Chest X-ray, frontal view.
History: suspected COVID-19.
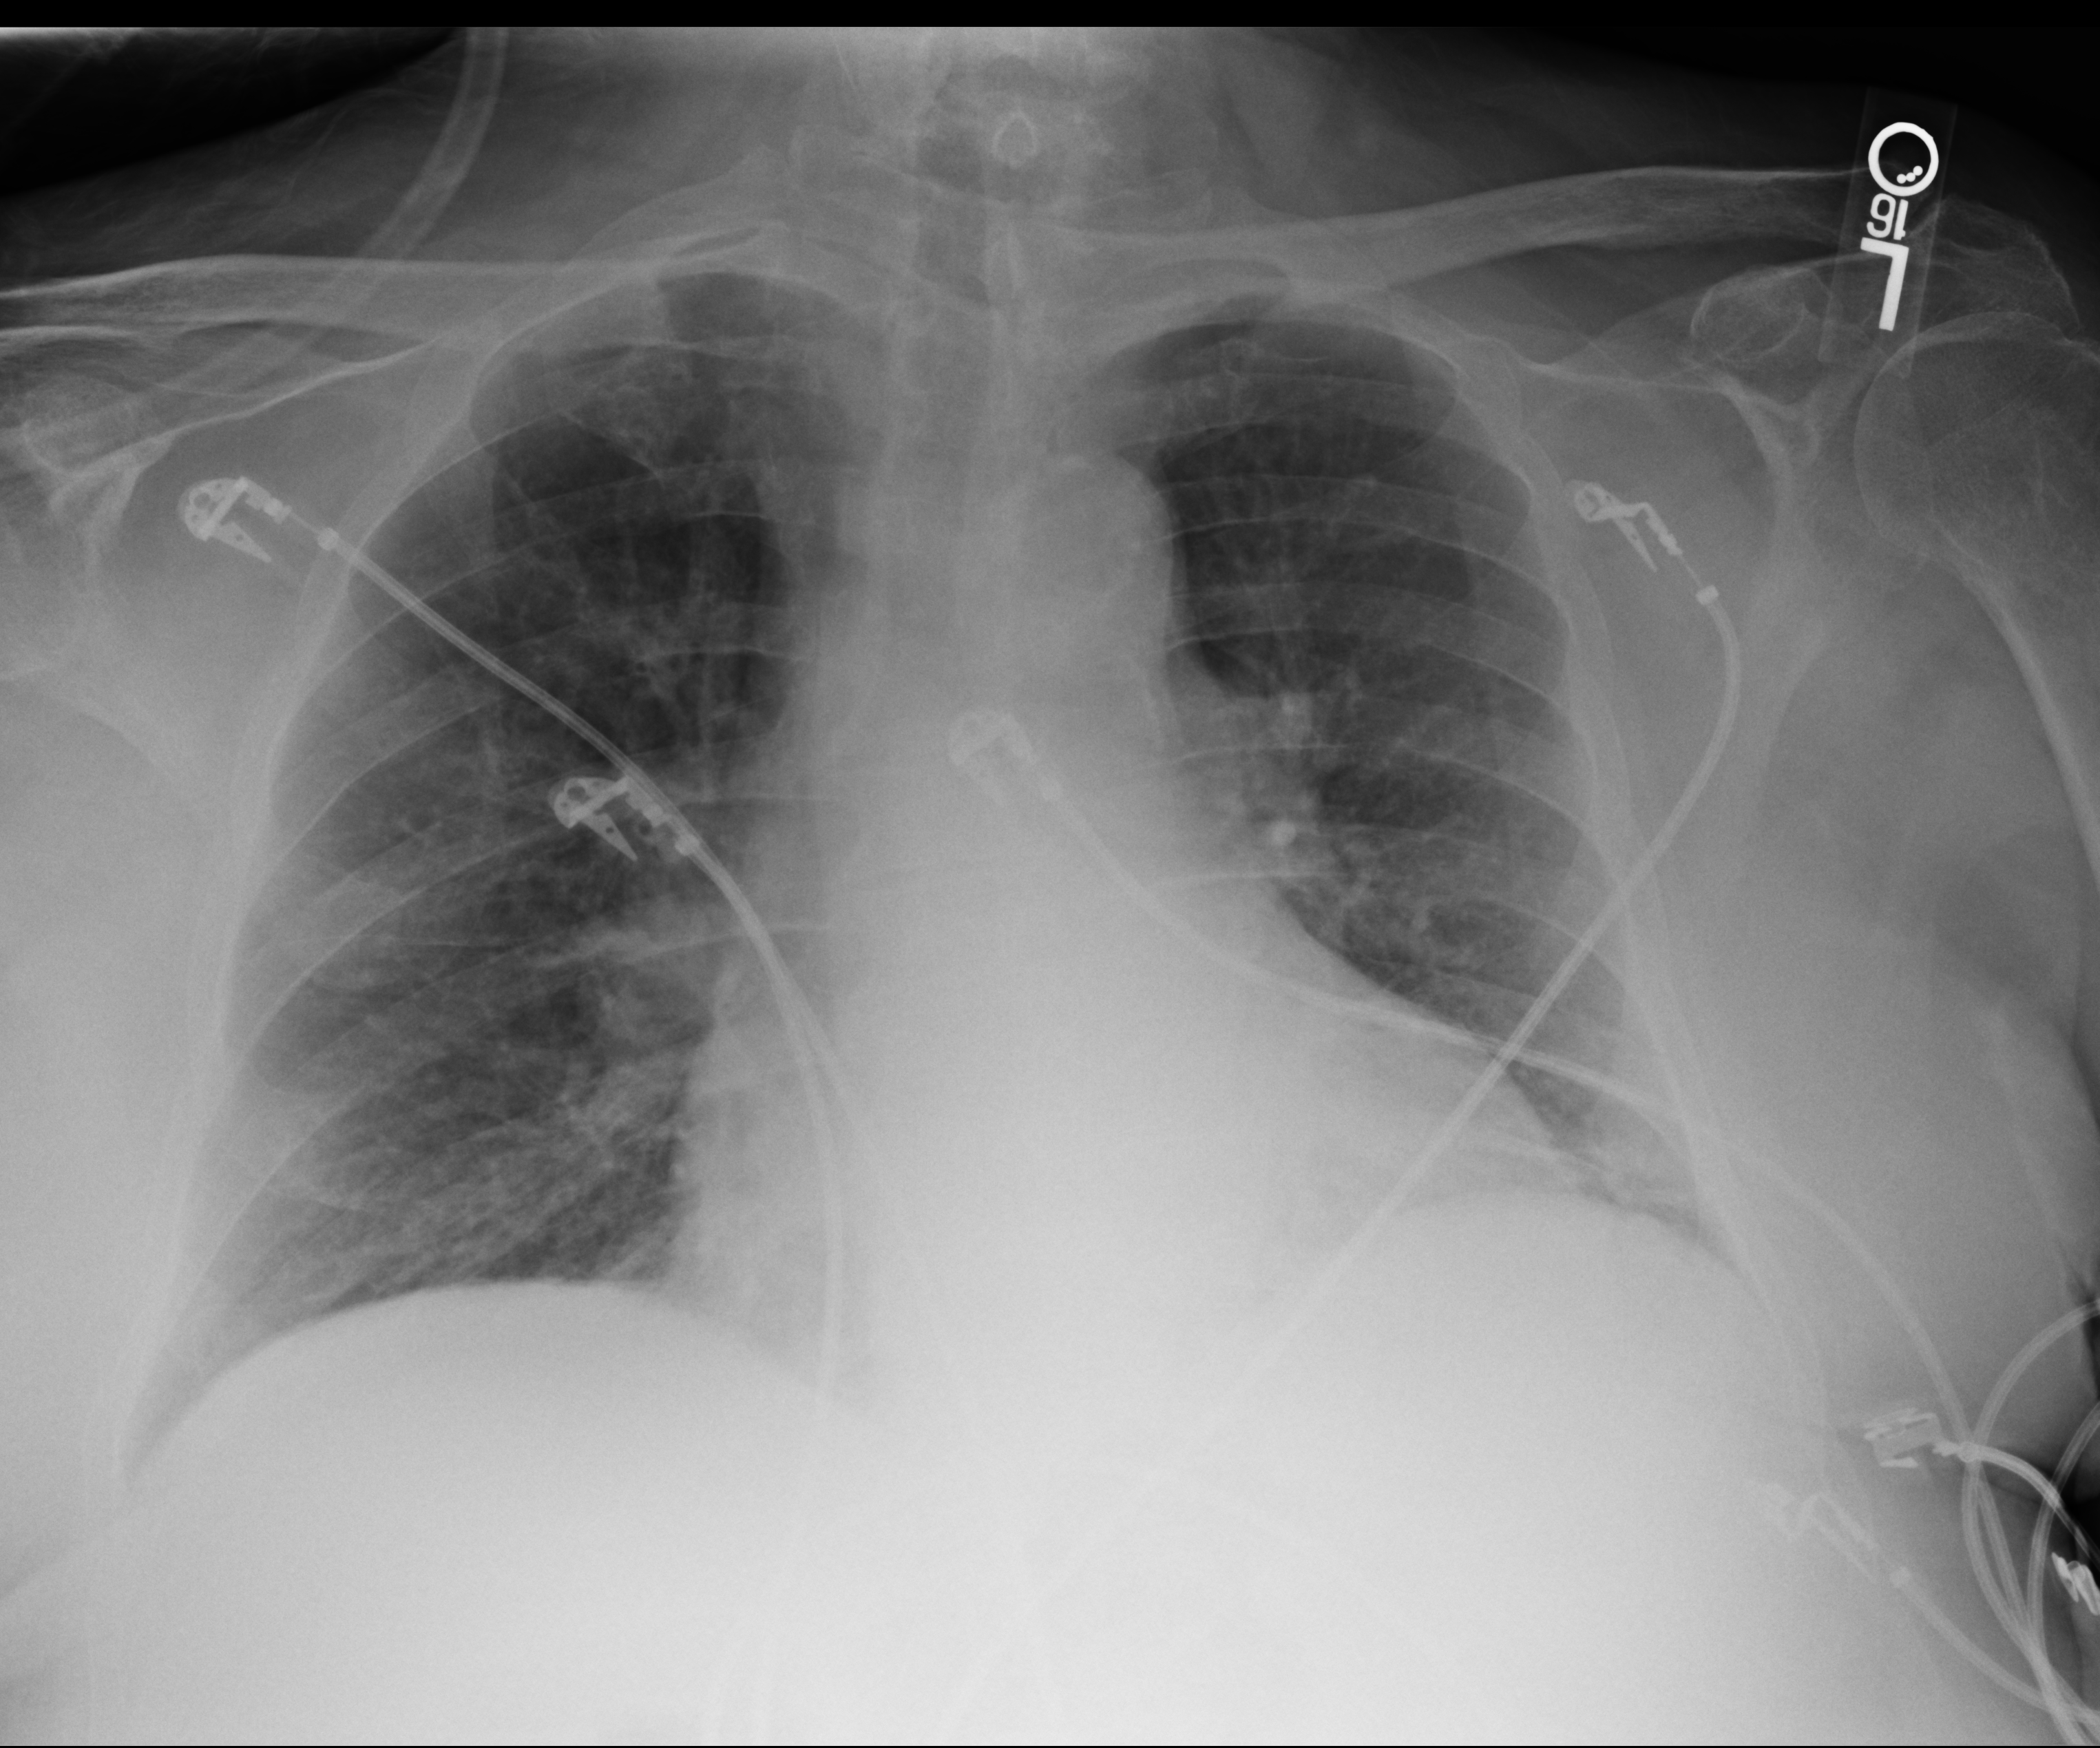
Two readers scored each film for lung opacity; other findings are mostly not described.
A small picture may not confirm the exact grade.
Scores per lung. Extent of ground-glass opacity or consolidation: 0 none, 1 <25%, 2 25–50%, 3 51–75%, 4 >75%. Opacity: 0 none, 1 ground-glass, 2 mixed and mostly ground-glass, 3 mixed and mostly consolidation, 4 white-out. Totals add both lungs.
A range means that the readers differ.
Right lung extent 1, opacity 1; left lung extent 1, opacity 1. Mean totals: extent 2 of 8, opacity 2 of 8.